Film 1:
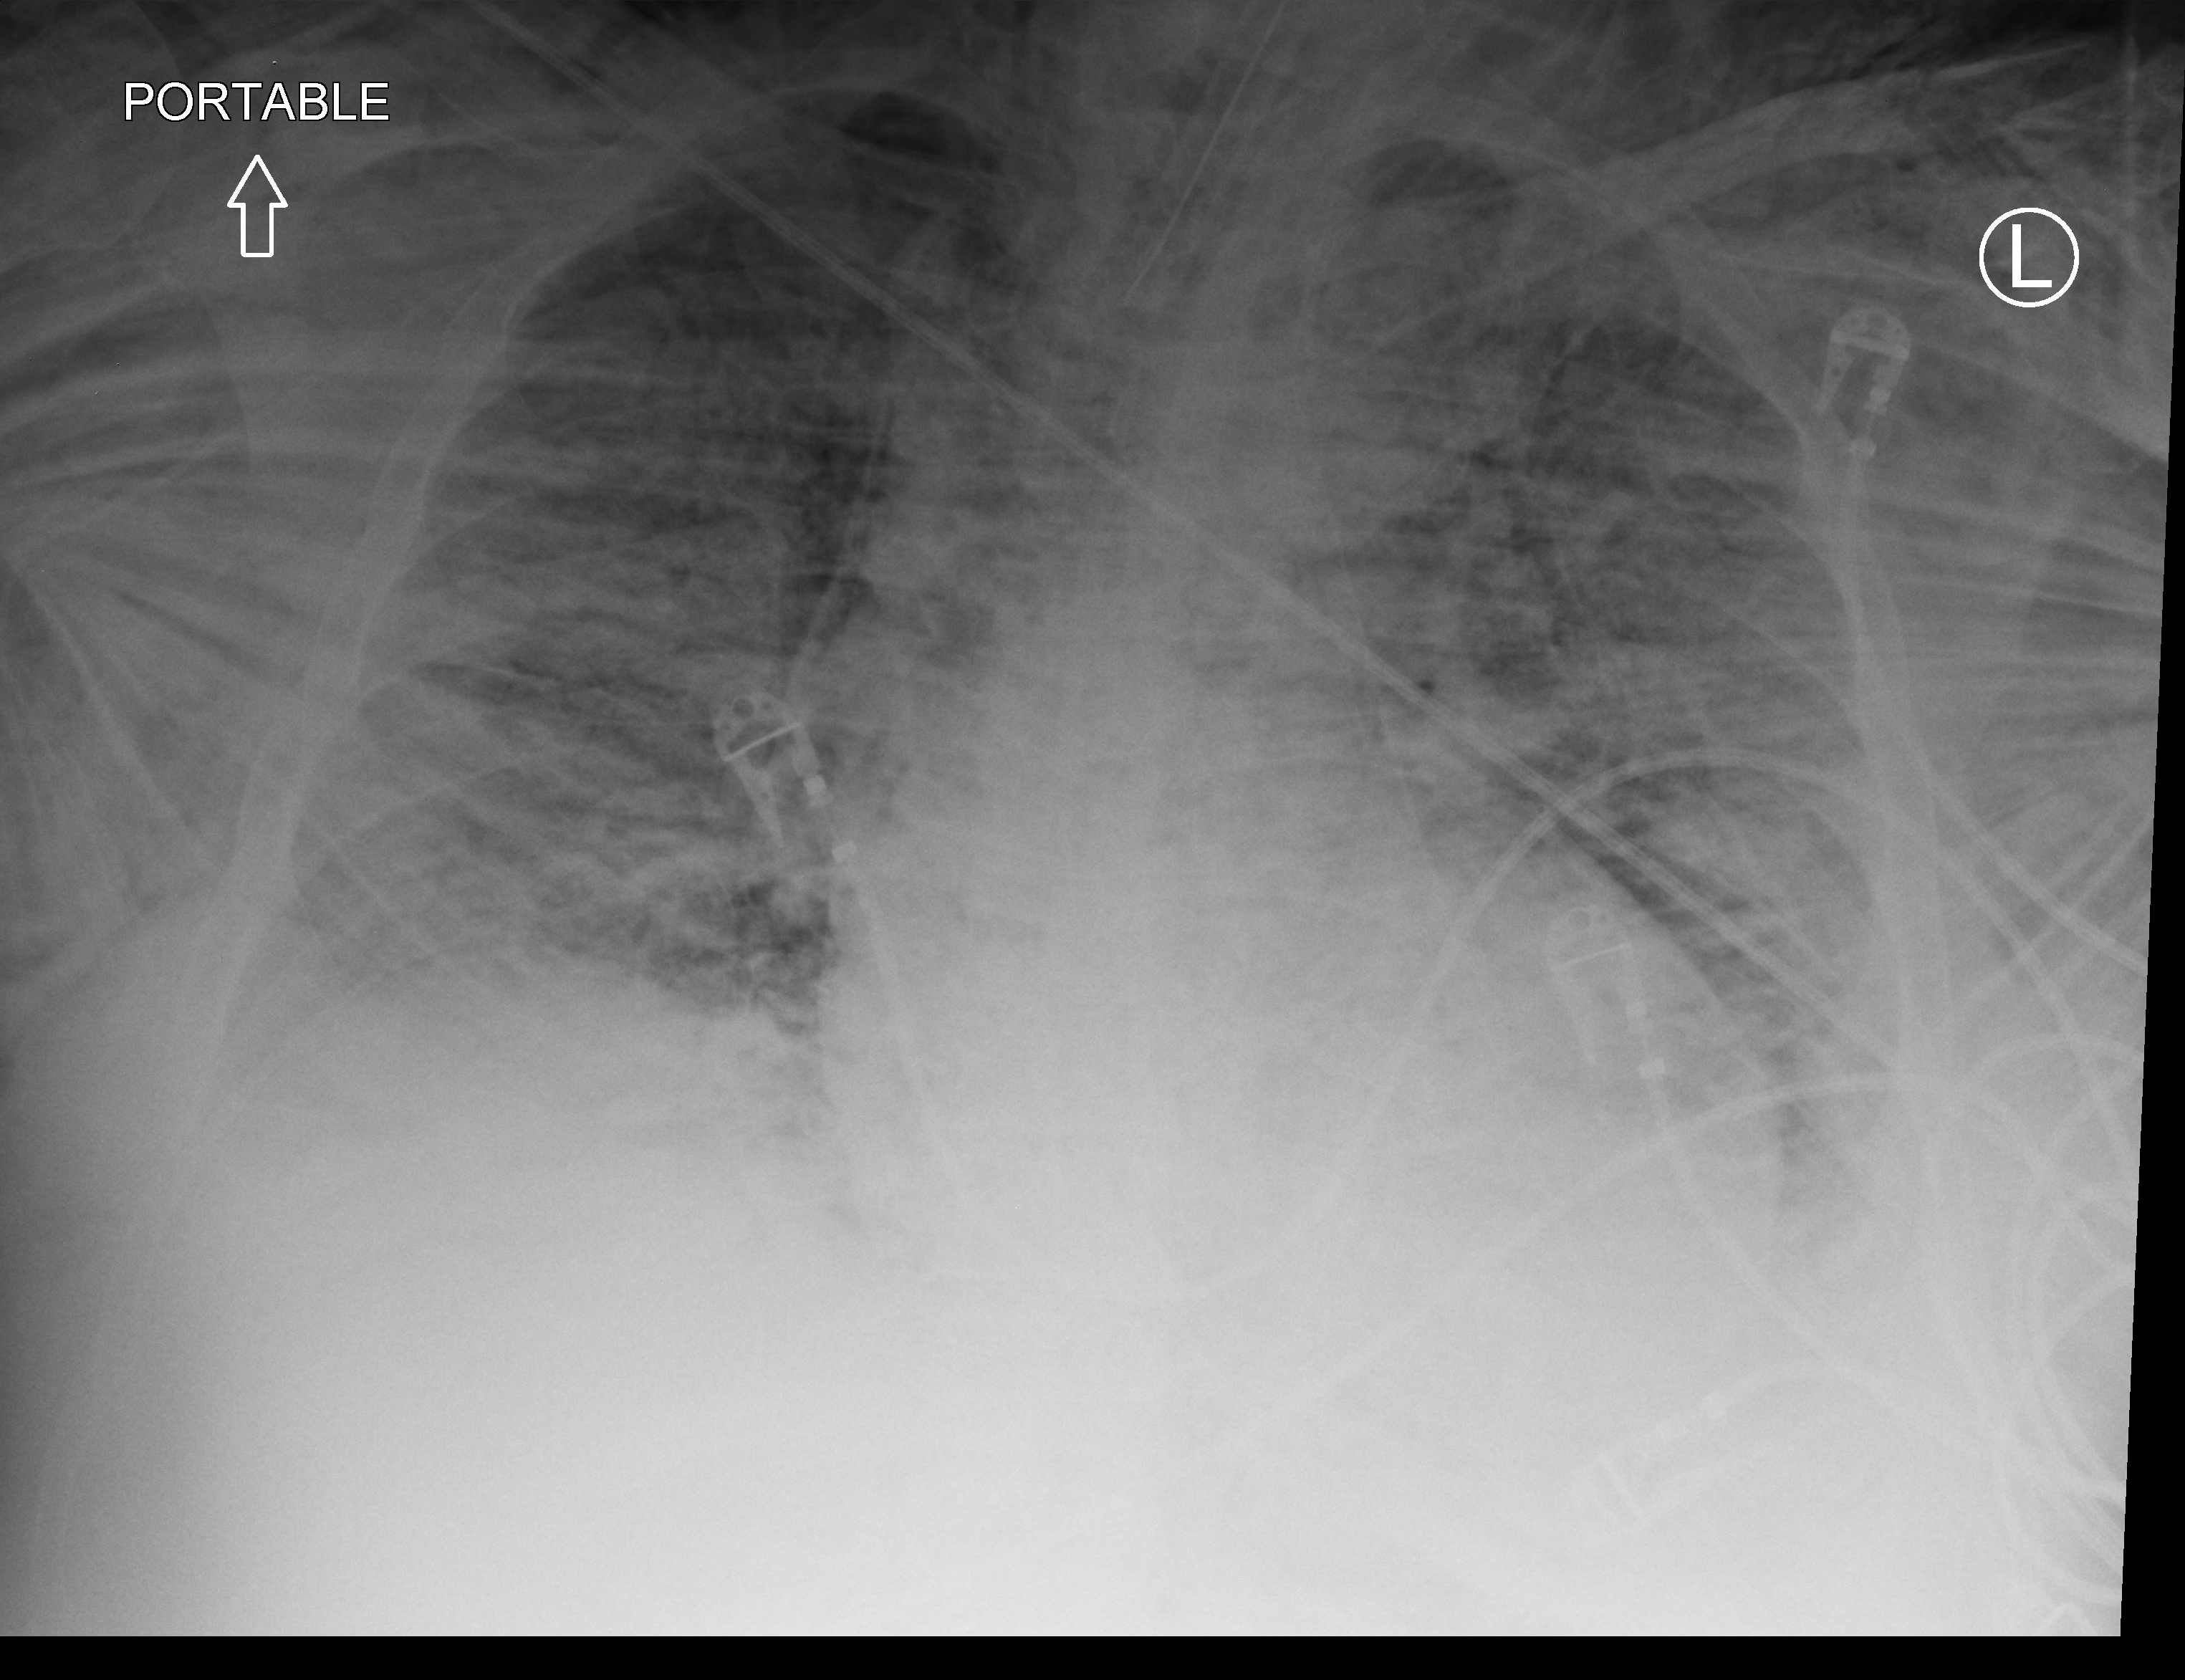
Chest X-ray, frontal view.
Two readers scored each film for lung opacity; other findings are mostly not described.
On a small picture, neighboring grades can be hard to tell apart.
Right lung: the densest grade of opacity (grade 4, white-out), involving over 75%. Left lung: the densest grade of opacity (grade 4, white-out), involving over 75%.
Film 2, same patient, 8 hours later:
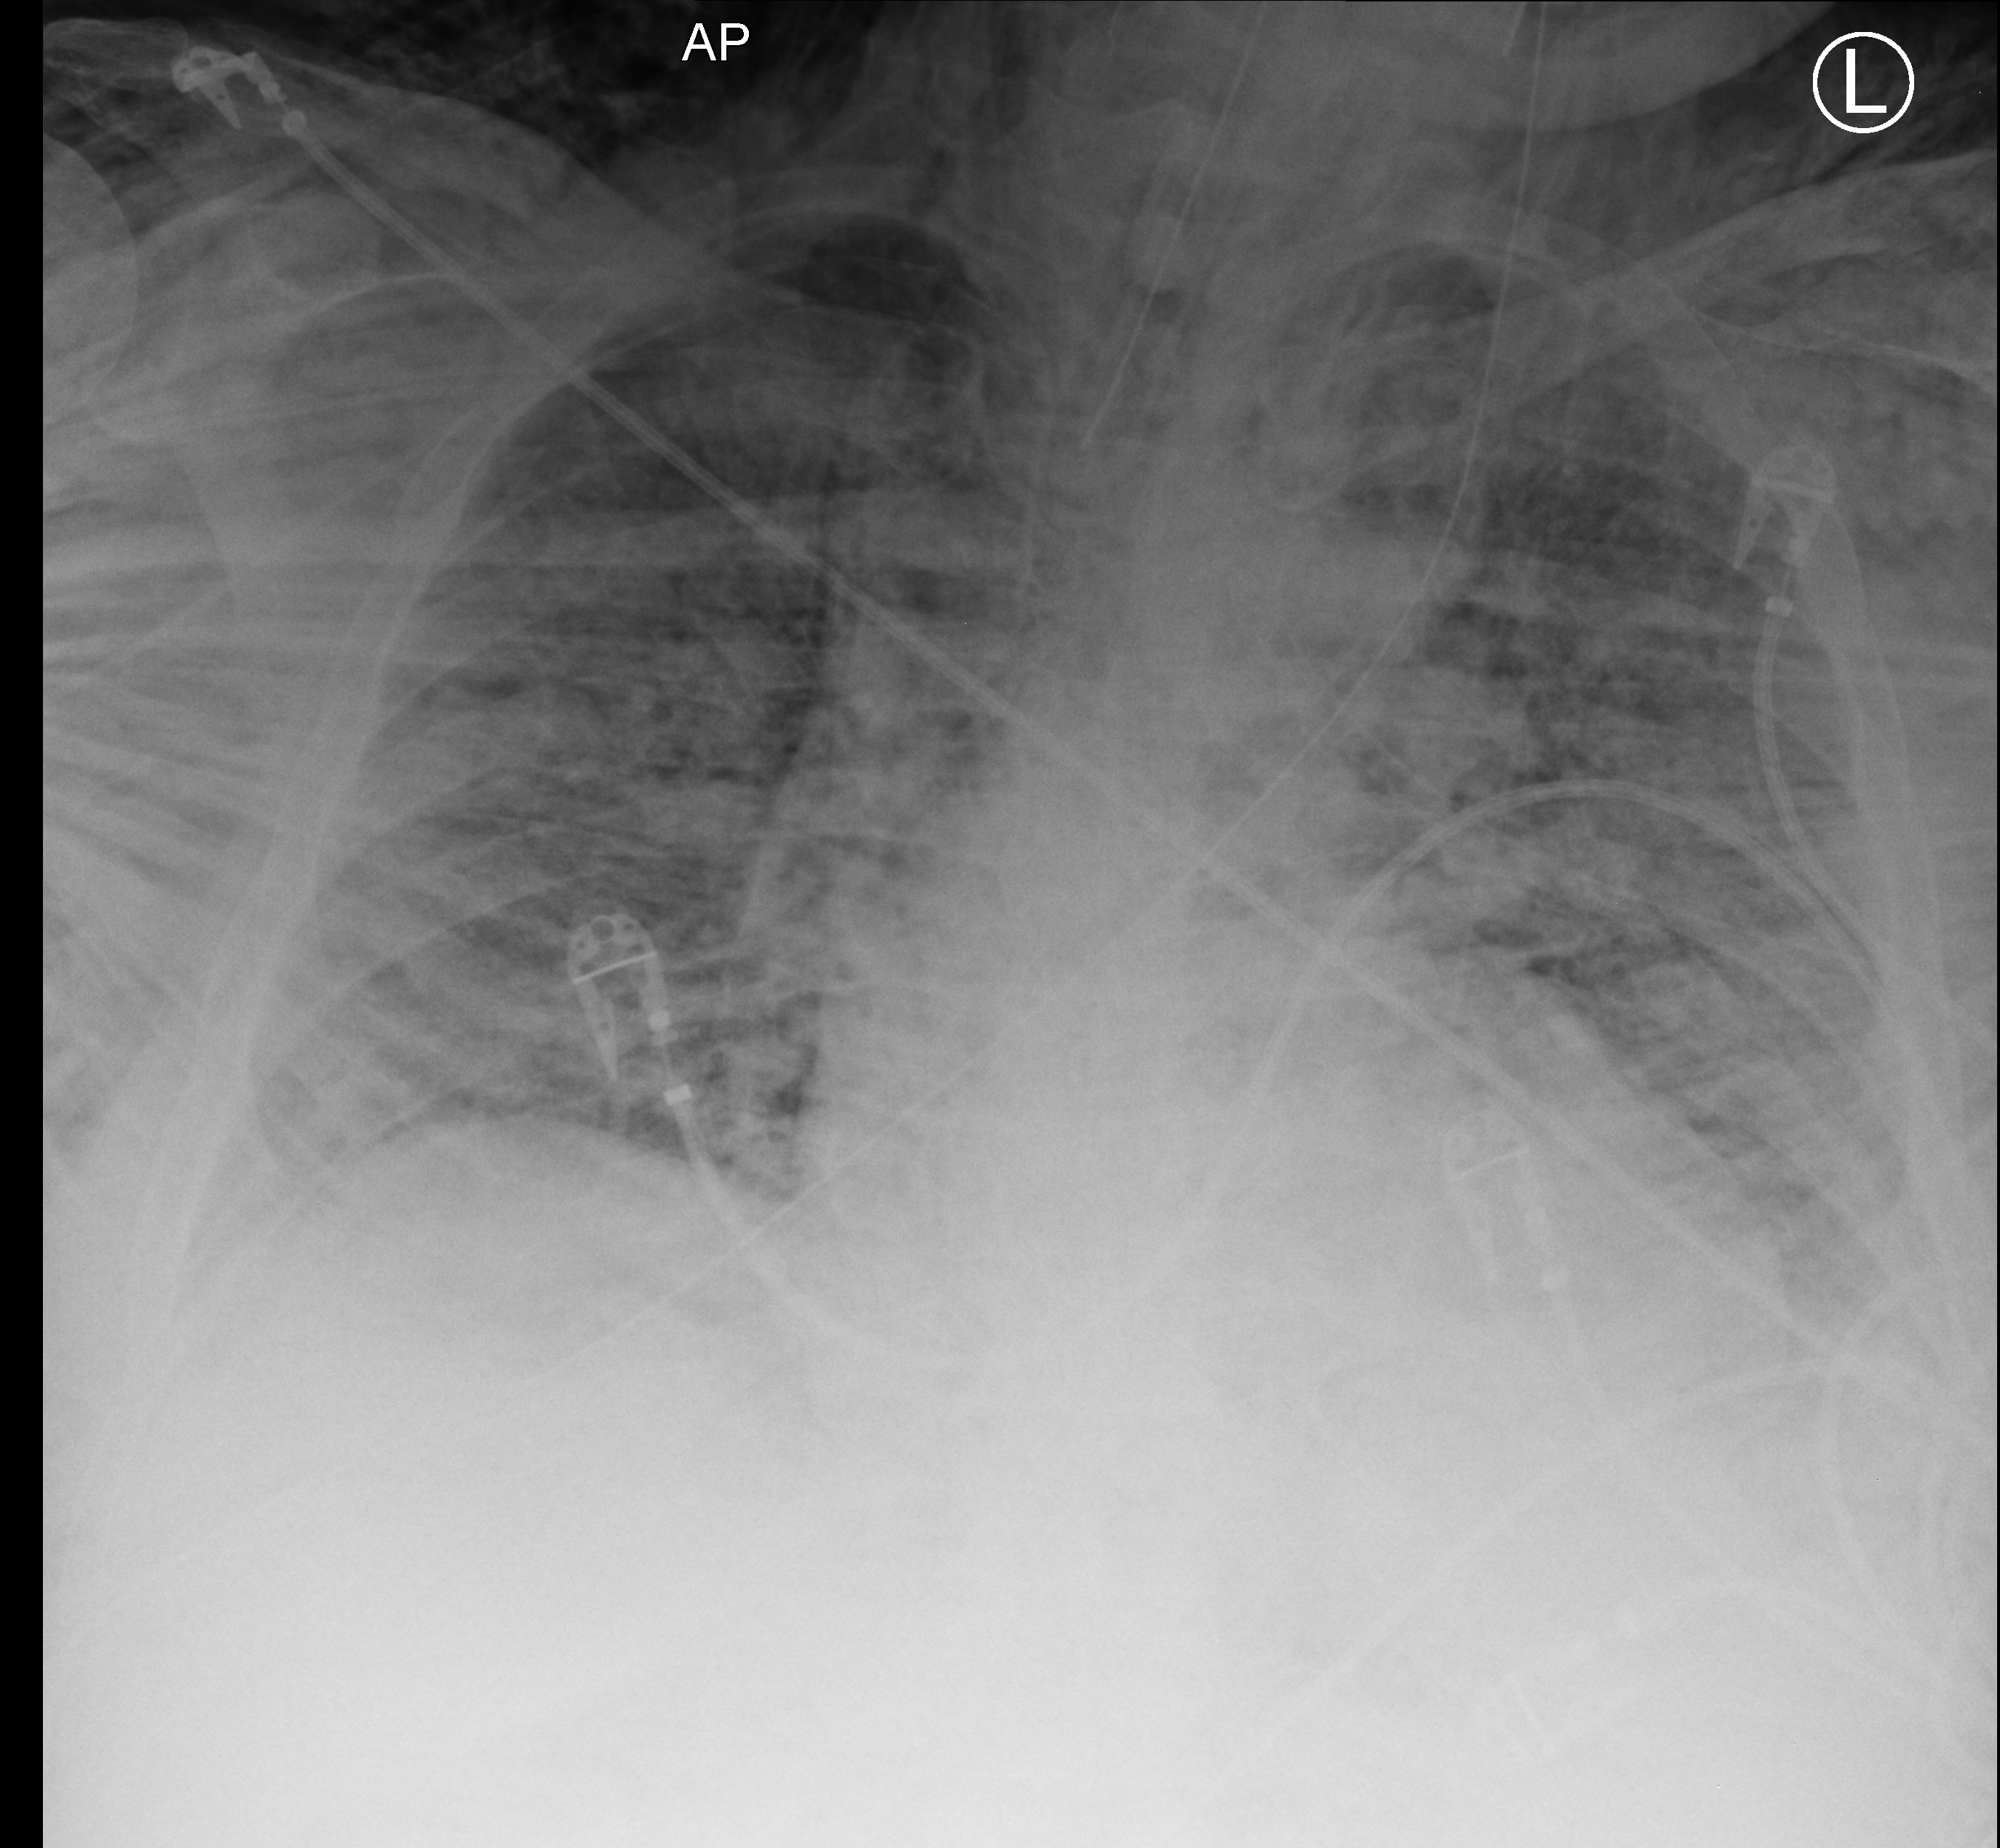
Right lung: the densest grade of opacity (grade 4, white-out), involving over 75%. Left lung: the densest grade of opacity (grade 4, white-out), involving over 75%.
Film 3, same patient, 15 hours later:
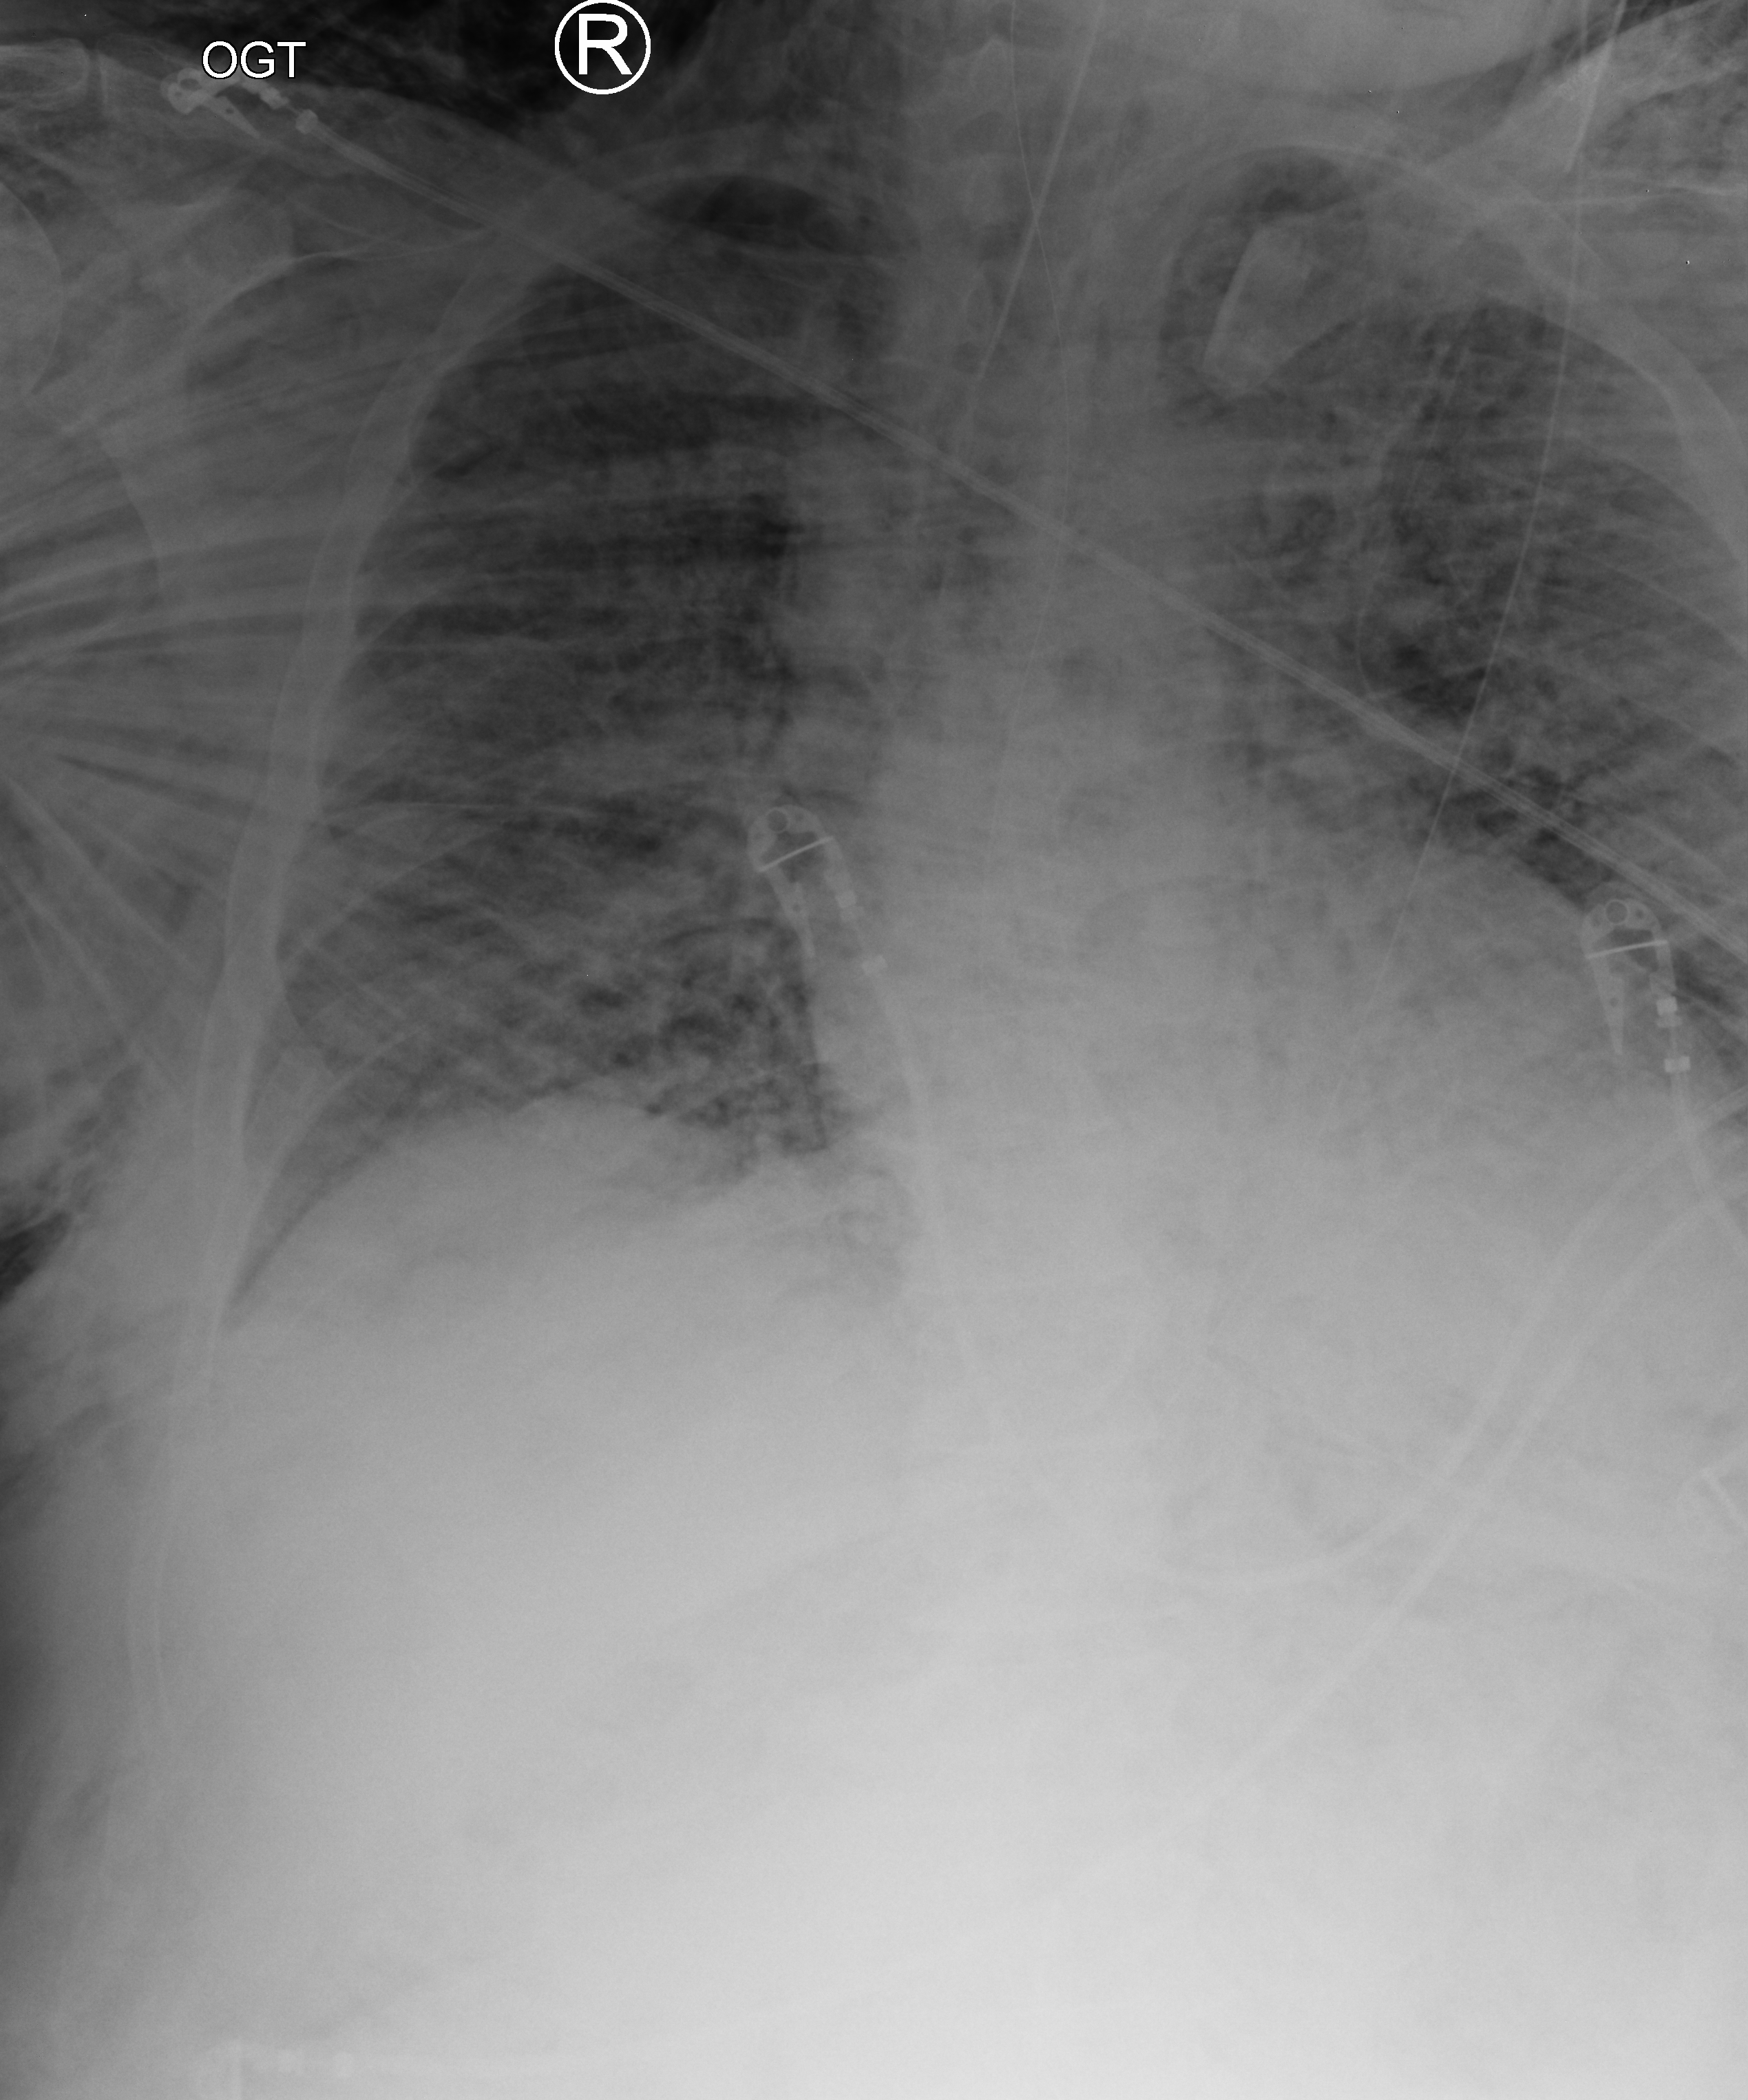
Right lung: the densest grade of opacity (grade 4, white-out), involving over 75%. Left lung: the densest grade of opacity (grade 4, white-out), involving over 75%.
Mean total extent is 8 of 8 on both the first and the last film.